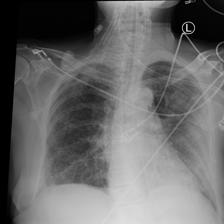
Chest X-ray, frontal view.
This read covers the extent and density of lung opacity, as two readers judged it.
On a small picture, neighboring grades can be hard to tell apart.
Right lung: one reader saw mixed opacity, mostly ground-glass, involving 51–75%; the other saw ground-glass opacity, involving over 75%. Left lung: mixed opacity, mostly ground-glass, involving 51–100% (readers differ).